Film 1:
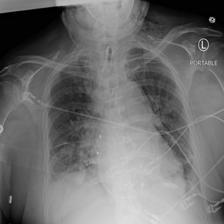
Frontal chest film.
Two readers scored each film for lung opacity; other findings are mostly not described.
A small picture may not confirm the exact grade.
Right lung: one reader saw ground-glass opacity, involving 25–50%; the other saw mixed opacity, mostly ground-glass, involving 25–50%. Left lung: one reader saw mixed opacity, mostly ground-glass, involving under 25%; the other saw mixed opacity, mostly ground-glass, involving 51–75%.
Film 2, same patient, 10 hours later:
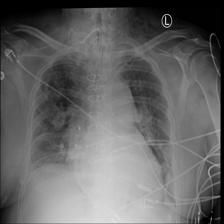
Right lung: one reader saw ground-glass opacity, involving 25–50%; the other saw mixed opacity, mostly ground-glass, involving 51–75%. Left lung: mixed opacity, mostly ground-glass, involving 25–75% (readers differ).
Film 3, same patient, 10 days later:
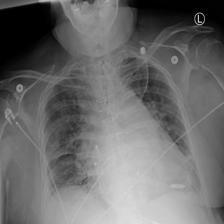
Right lung: one reader saw ground-glass opacity, involving 51–75%; the other saw mixed opacity, mostly ground-glass, involving 51–75%. Left lung: one reader saw ground-glass opacity, involving 25–50%; the other saw mixed opacity, mostly ground-glass, involving 51–75%.
Mean total extent rose from 4 of 8 on the first film to 5.5 on the last.